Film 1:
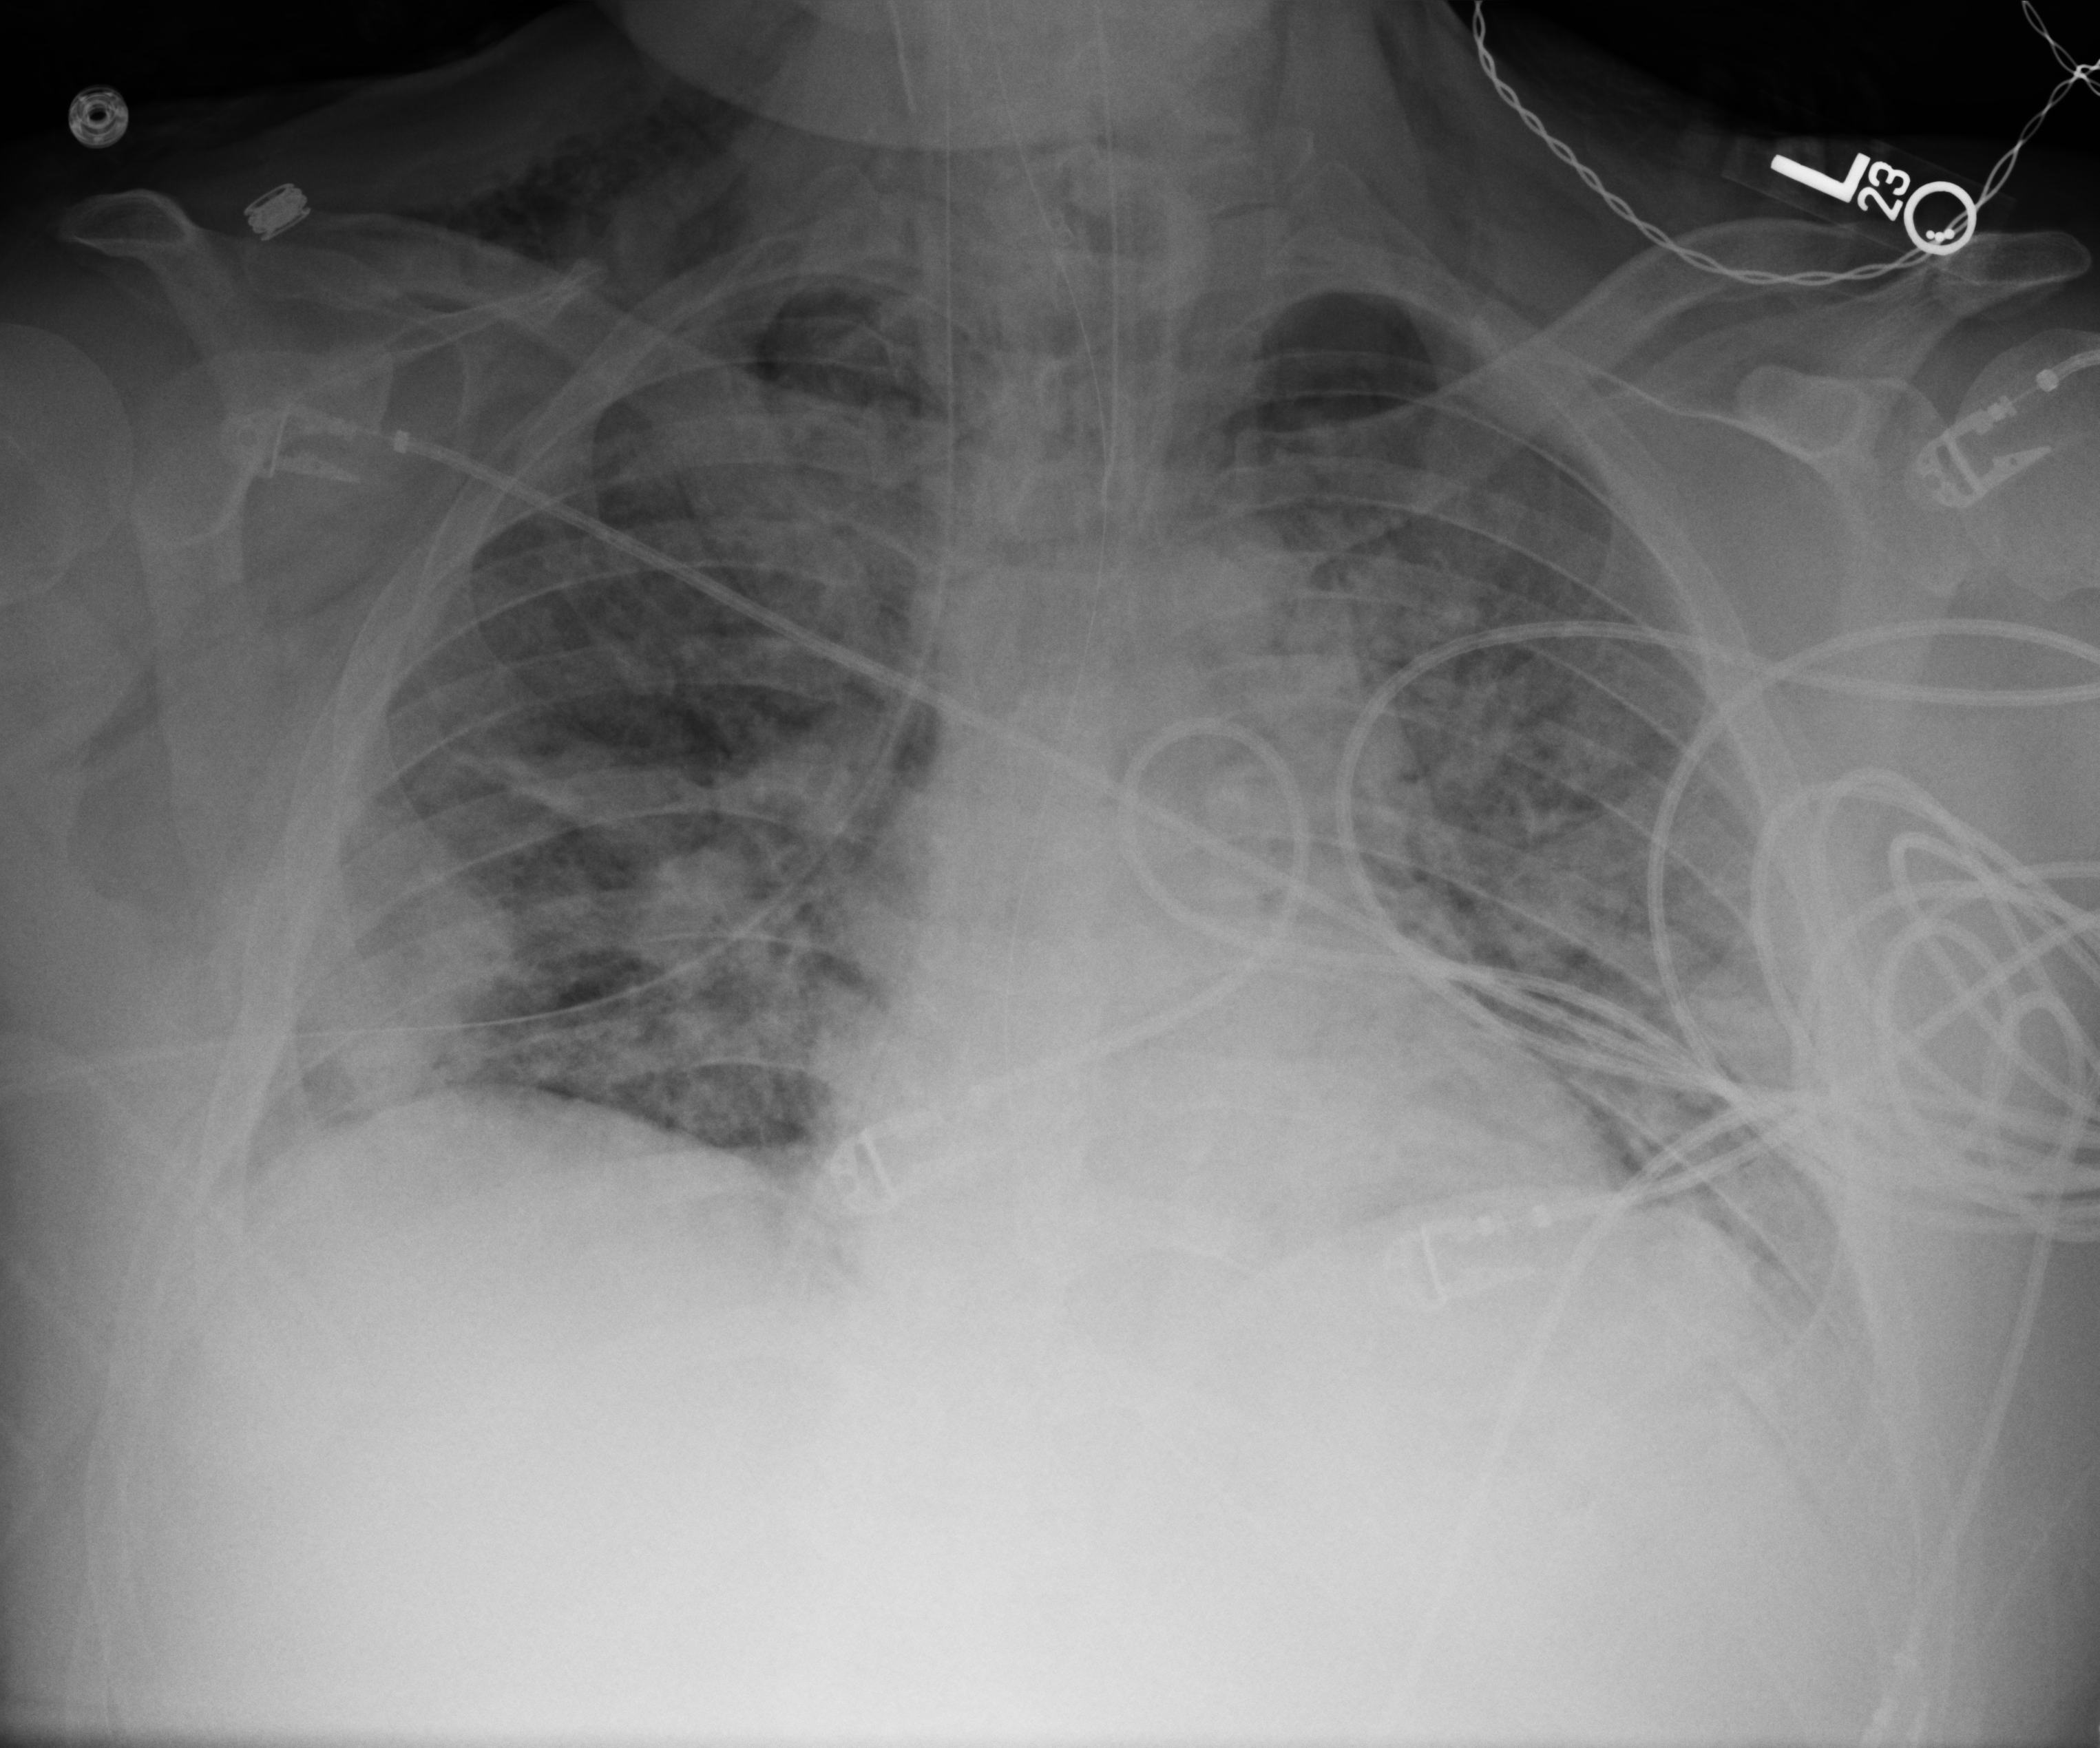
Frontal chest film.
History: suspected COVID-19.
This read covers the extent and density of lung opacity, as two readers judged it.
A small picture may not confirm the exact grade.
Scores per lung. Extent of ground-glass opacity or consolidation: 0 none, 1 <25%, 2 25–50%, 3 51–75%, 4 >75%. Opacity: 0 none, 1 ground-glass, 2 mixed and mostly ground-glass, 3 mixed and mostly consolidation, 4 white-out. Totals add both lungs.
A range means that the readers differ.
Right lung extent 4, opacity 3; left lung extent 4, opacity 3. Mean totals: extent 8 of 8, opacity 6 of 8.
Note: left pneumothorax.
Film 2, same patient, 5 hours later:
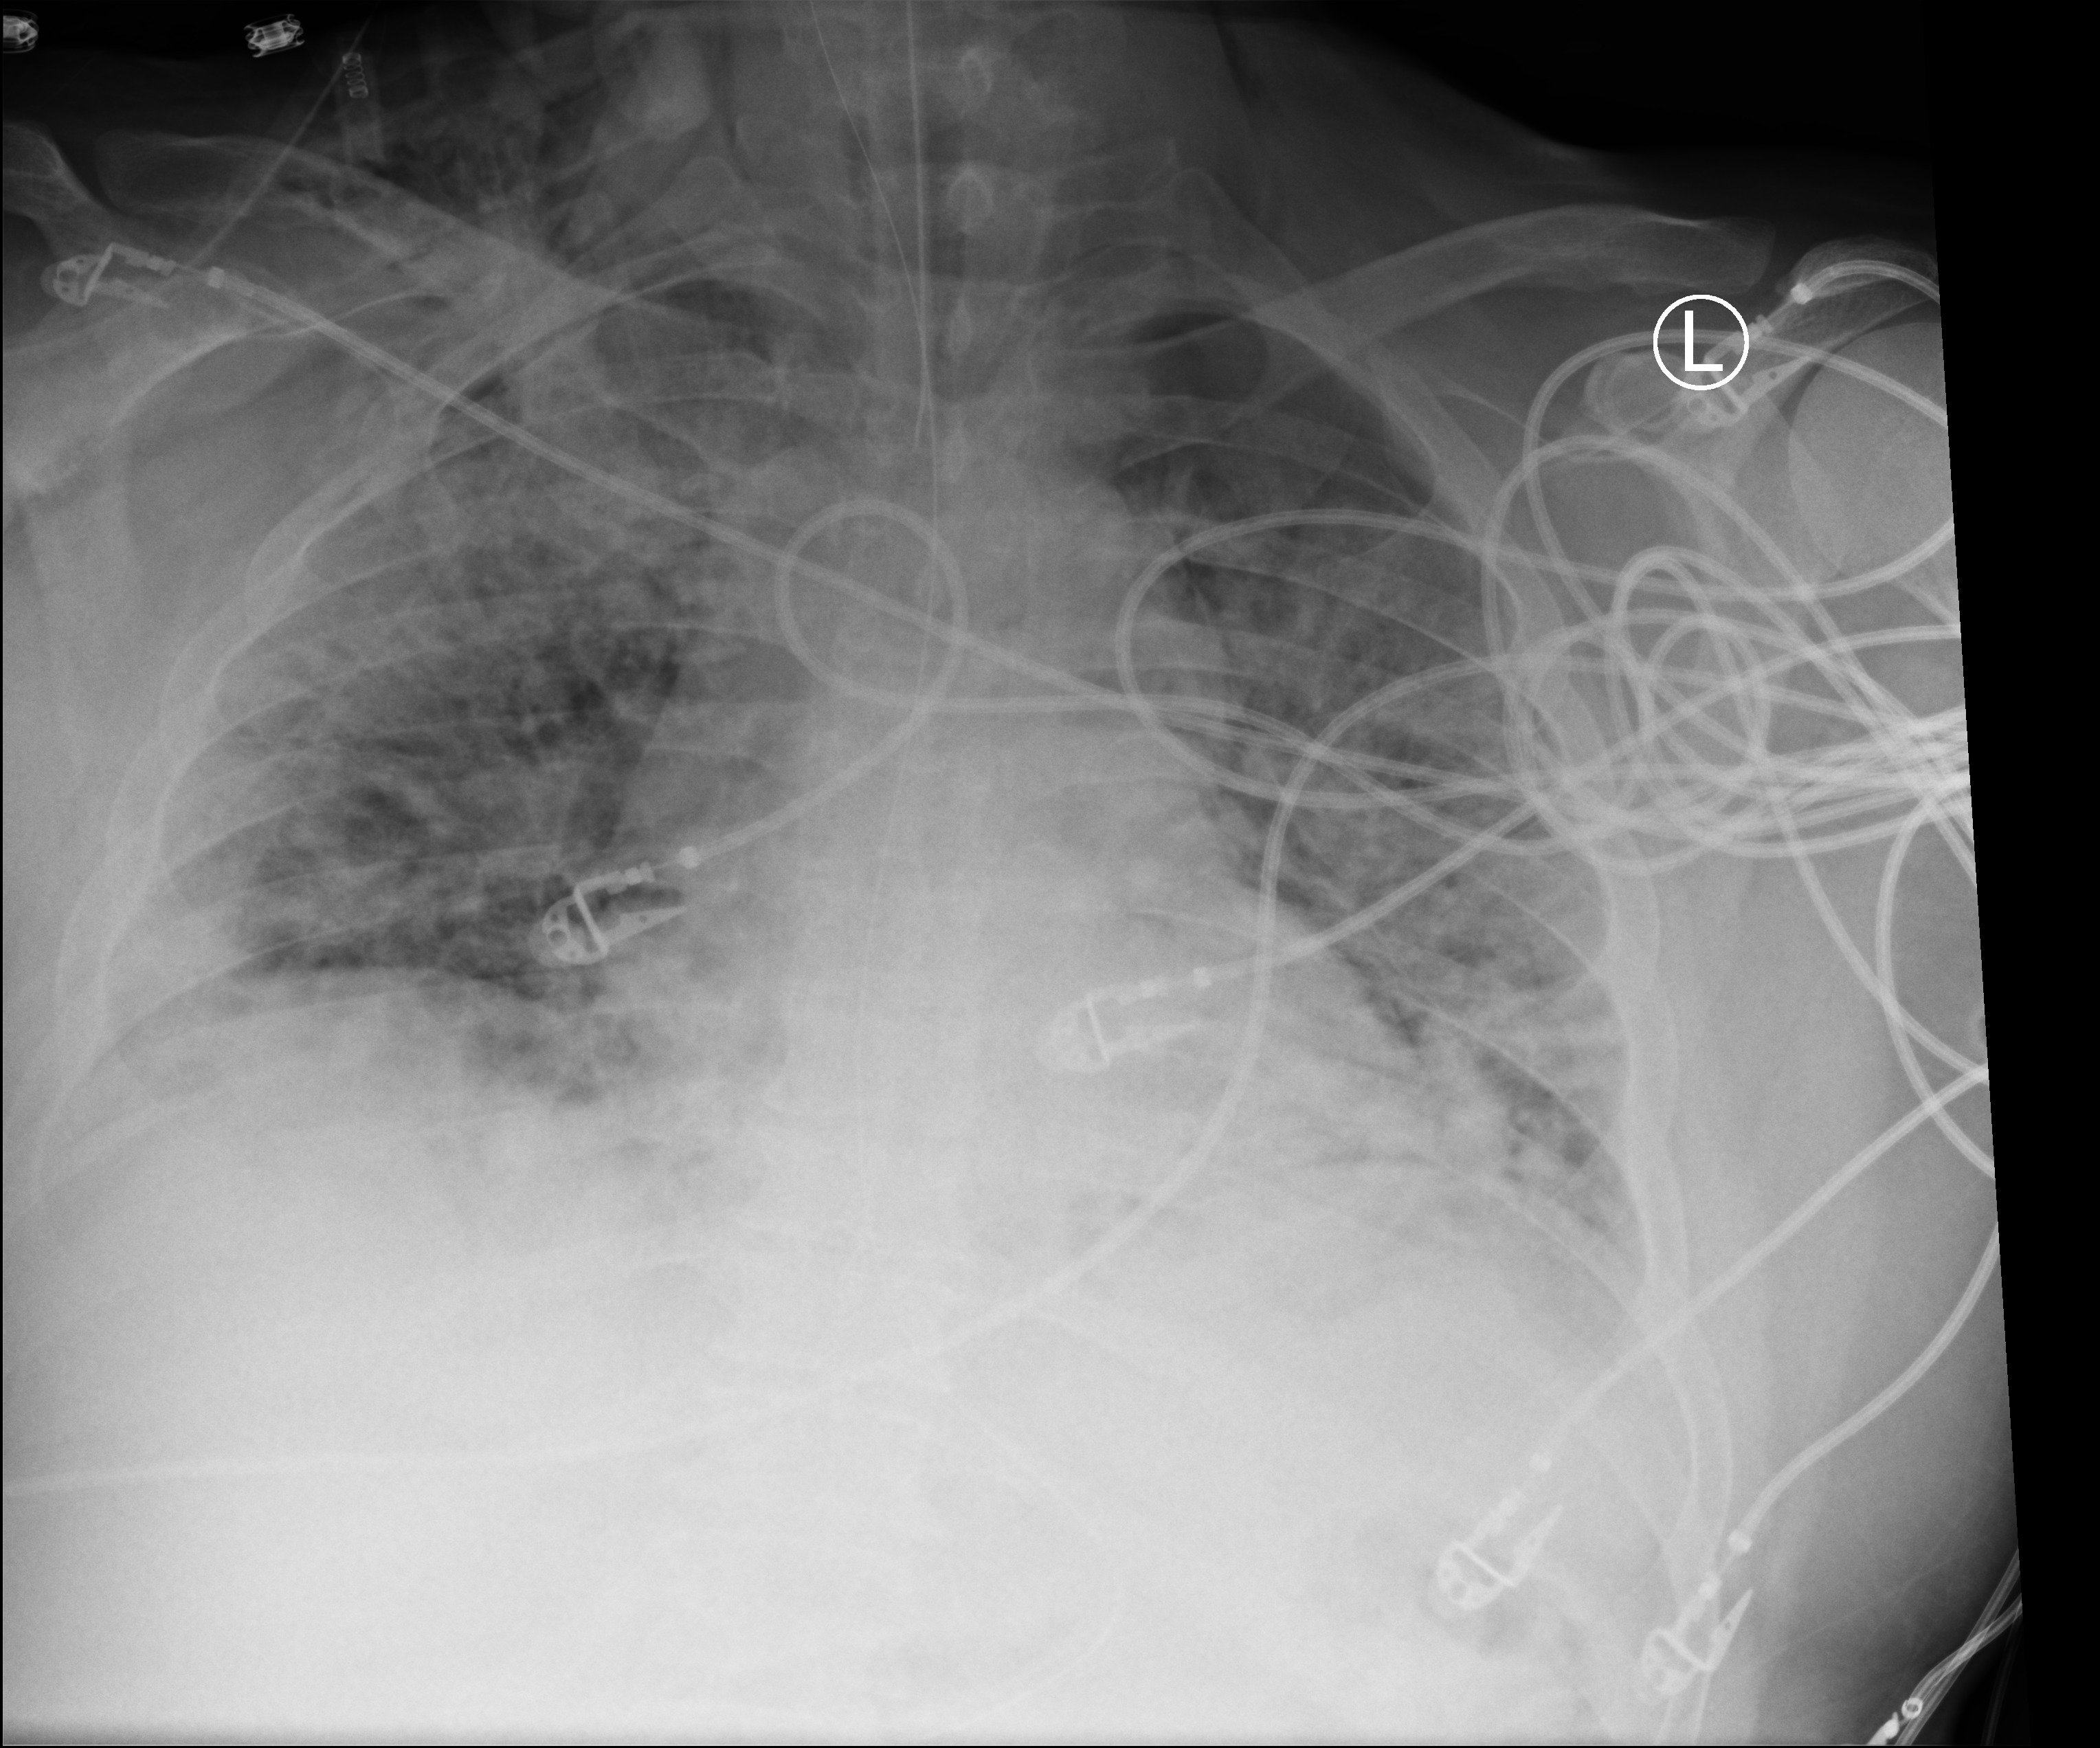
Right lung extent 4, opacity 3; left lung extent 4, opacity 2. Mean totals: extent 8 of 8, opacity 5 of 8.
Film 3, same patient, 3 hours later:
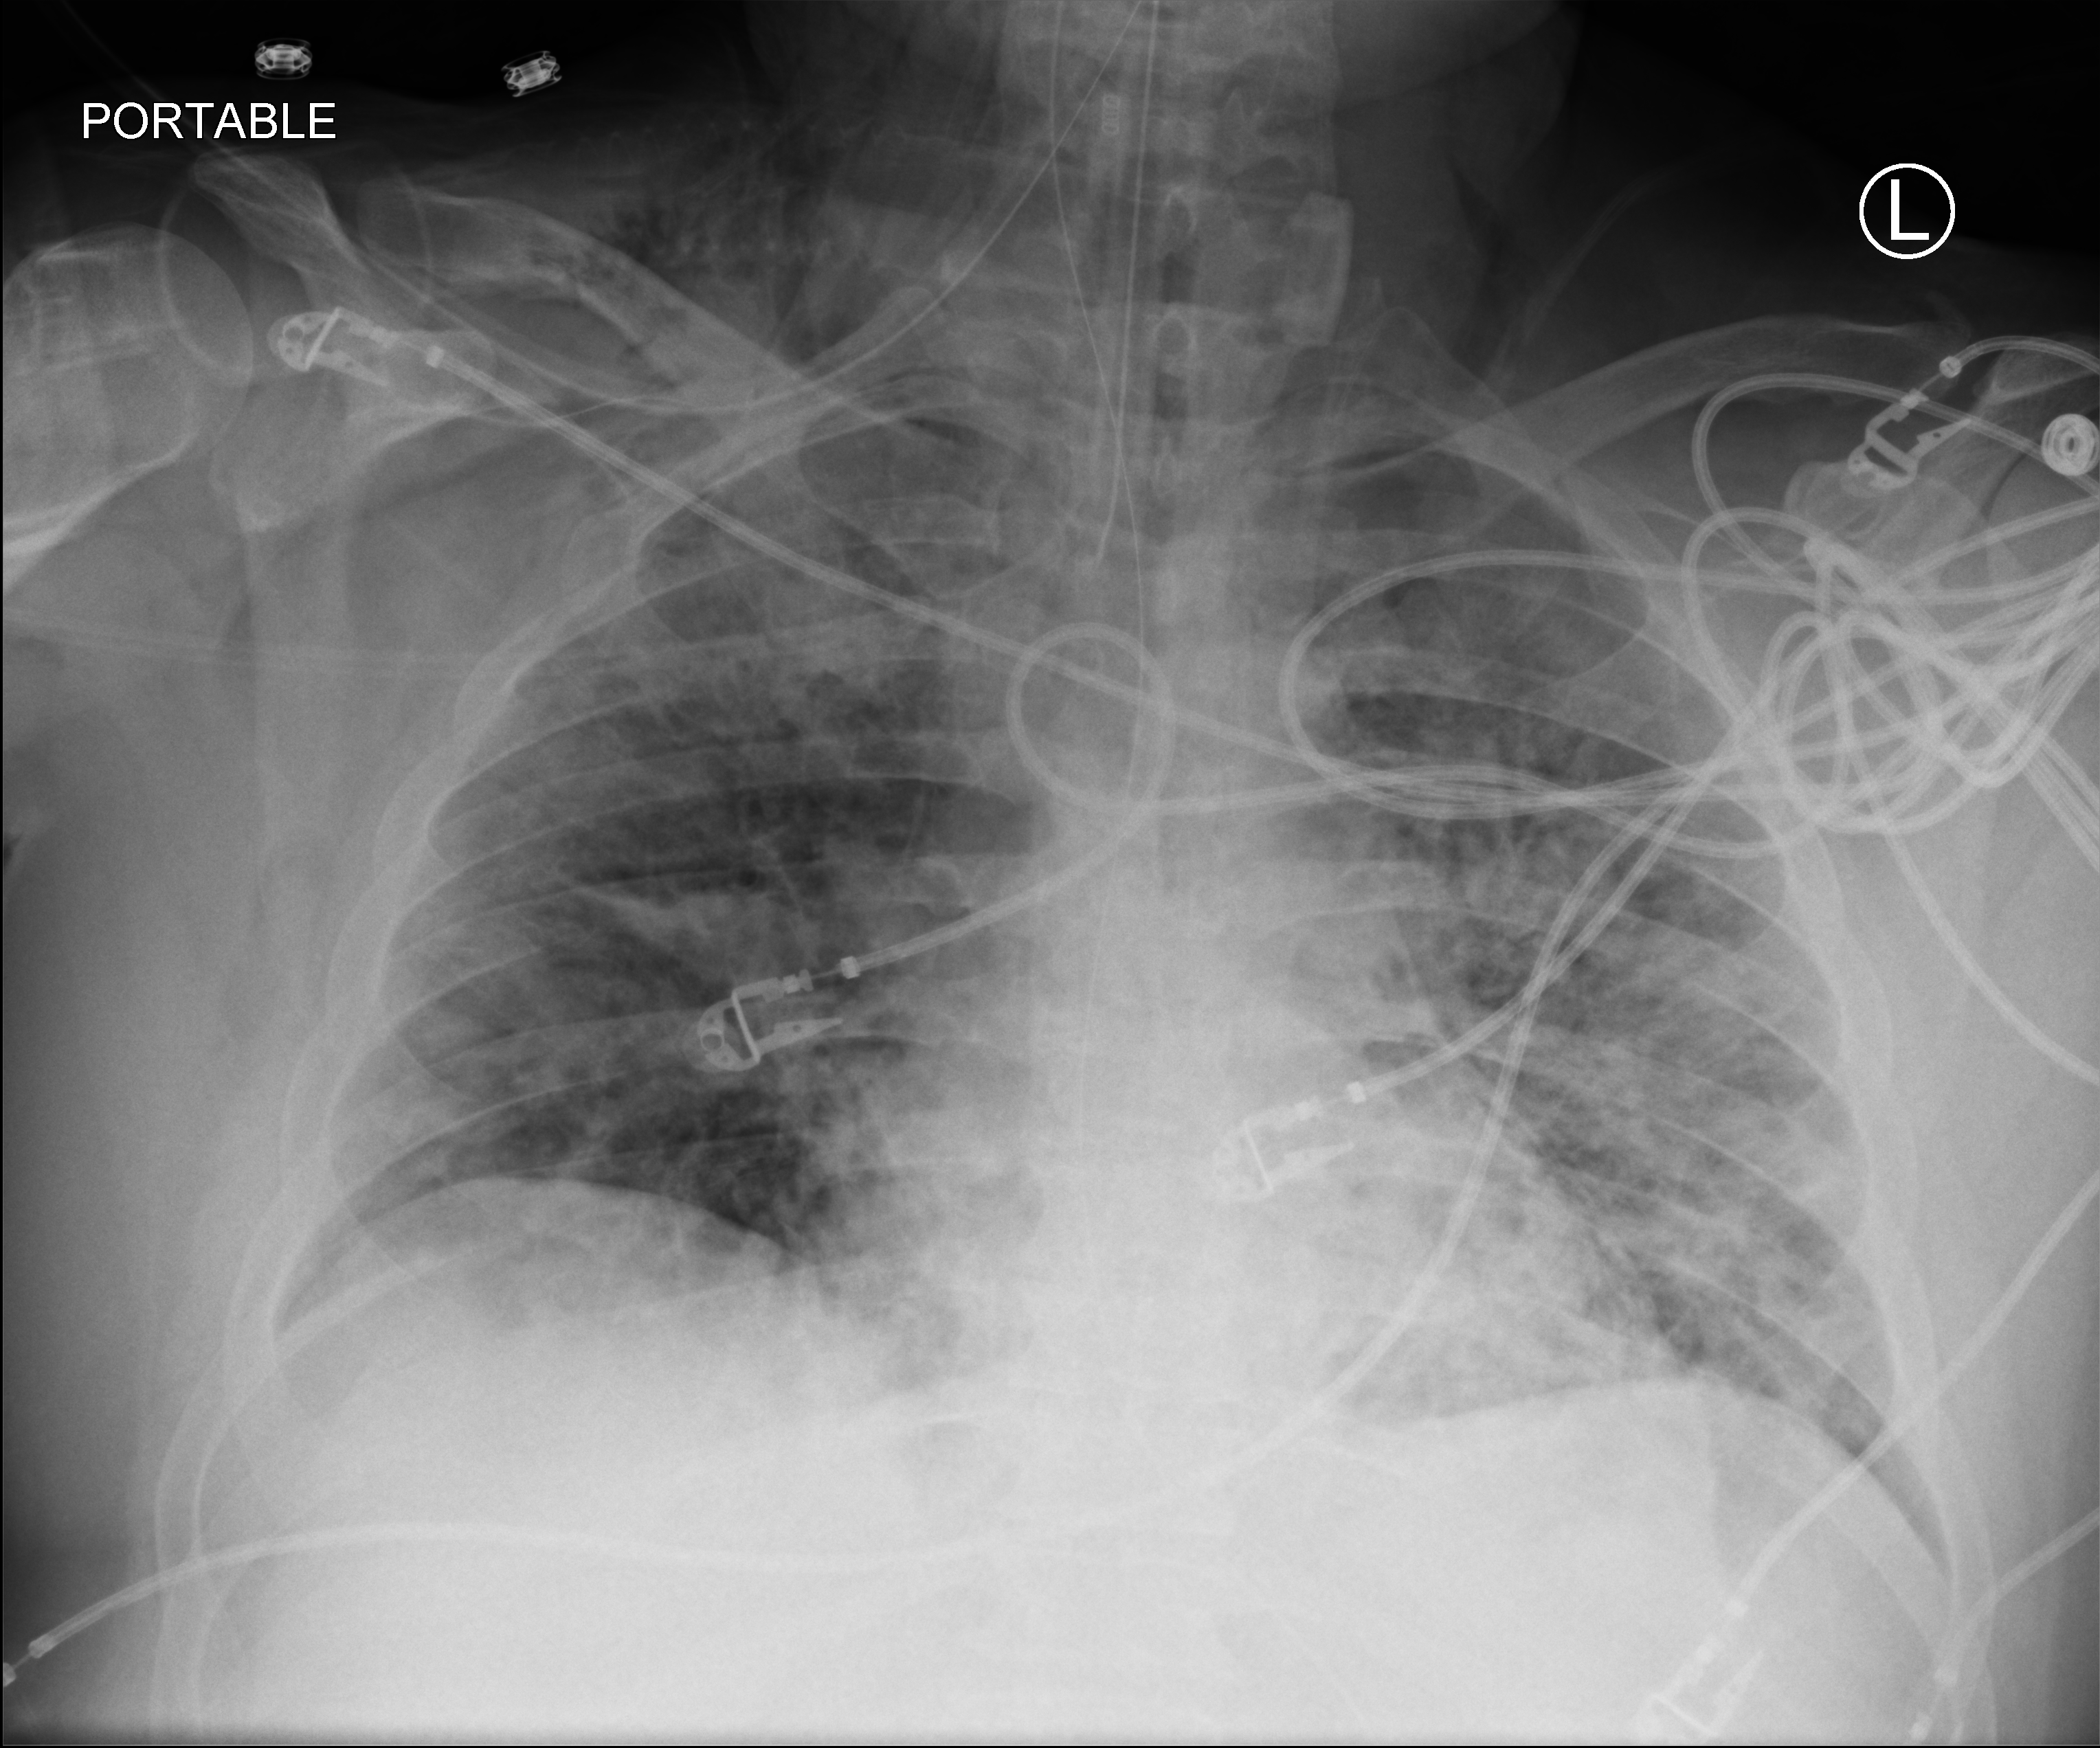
Right lung extent 3–4, opacity 2; left lung extent 4, opacity 2. Mean totals: extent 7.5 of 8, opacity 4 of 8.
Mean total extent fell from 8 of 8 on the first film to 7.5 on the last.